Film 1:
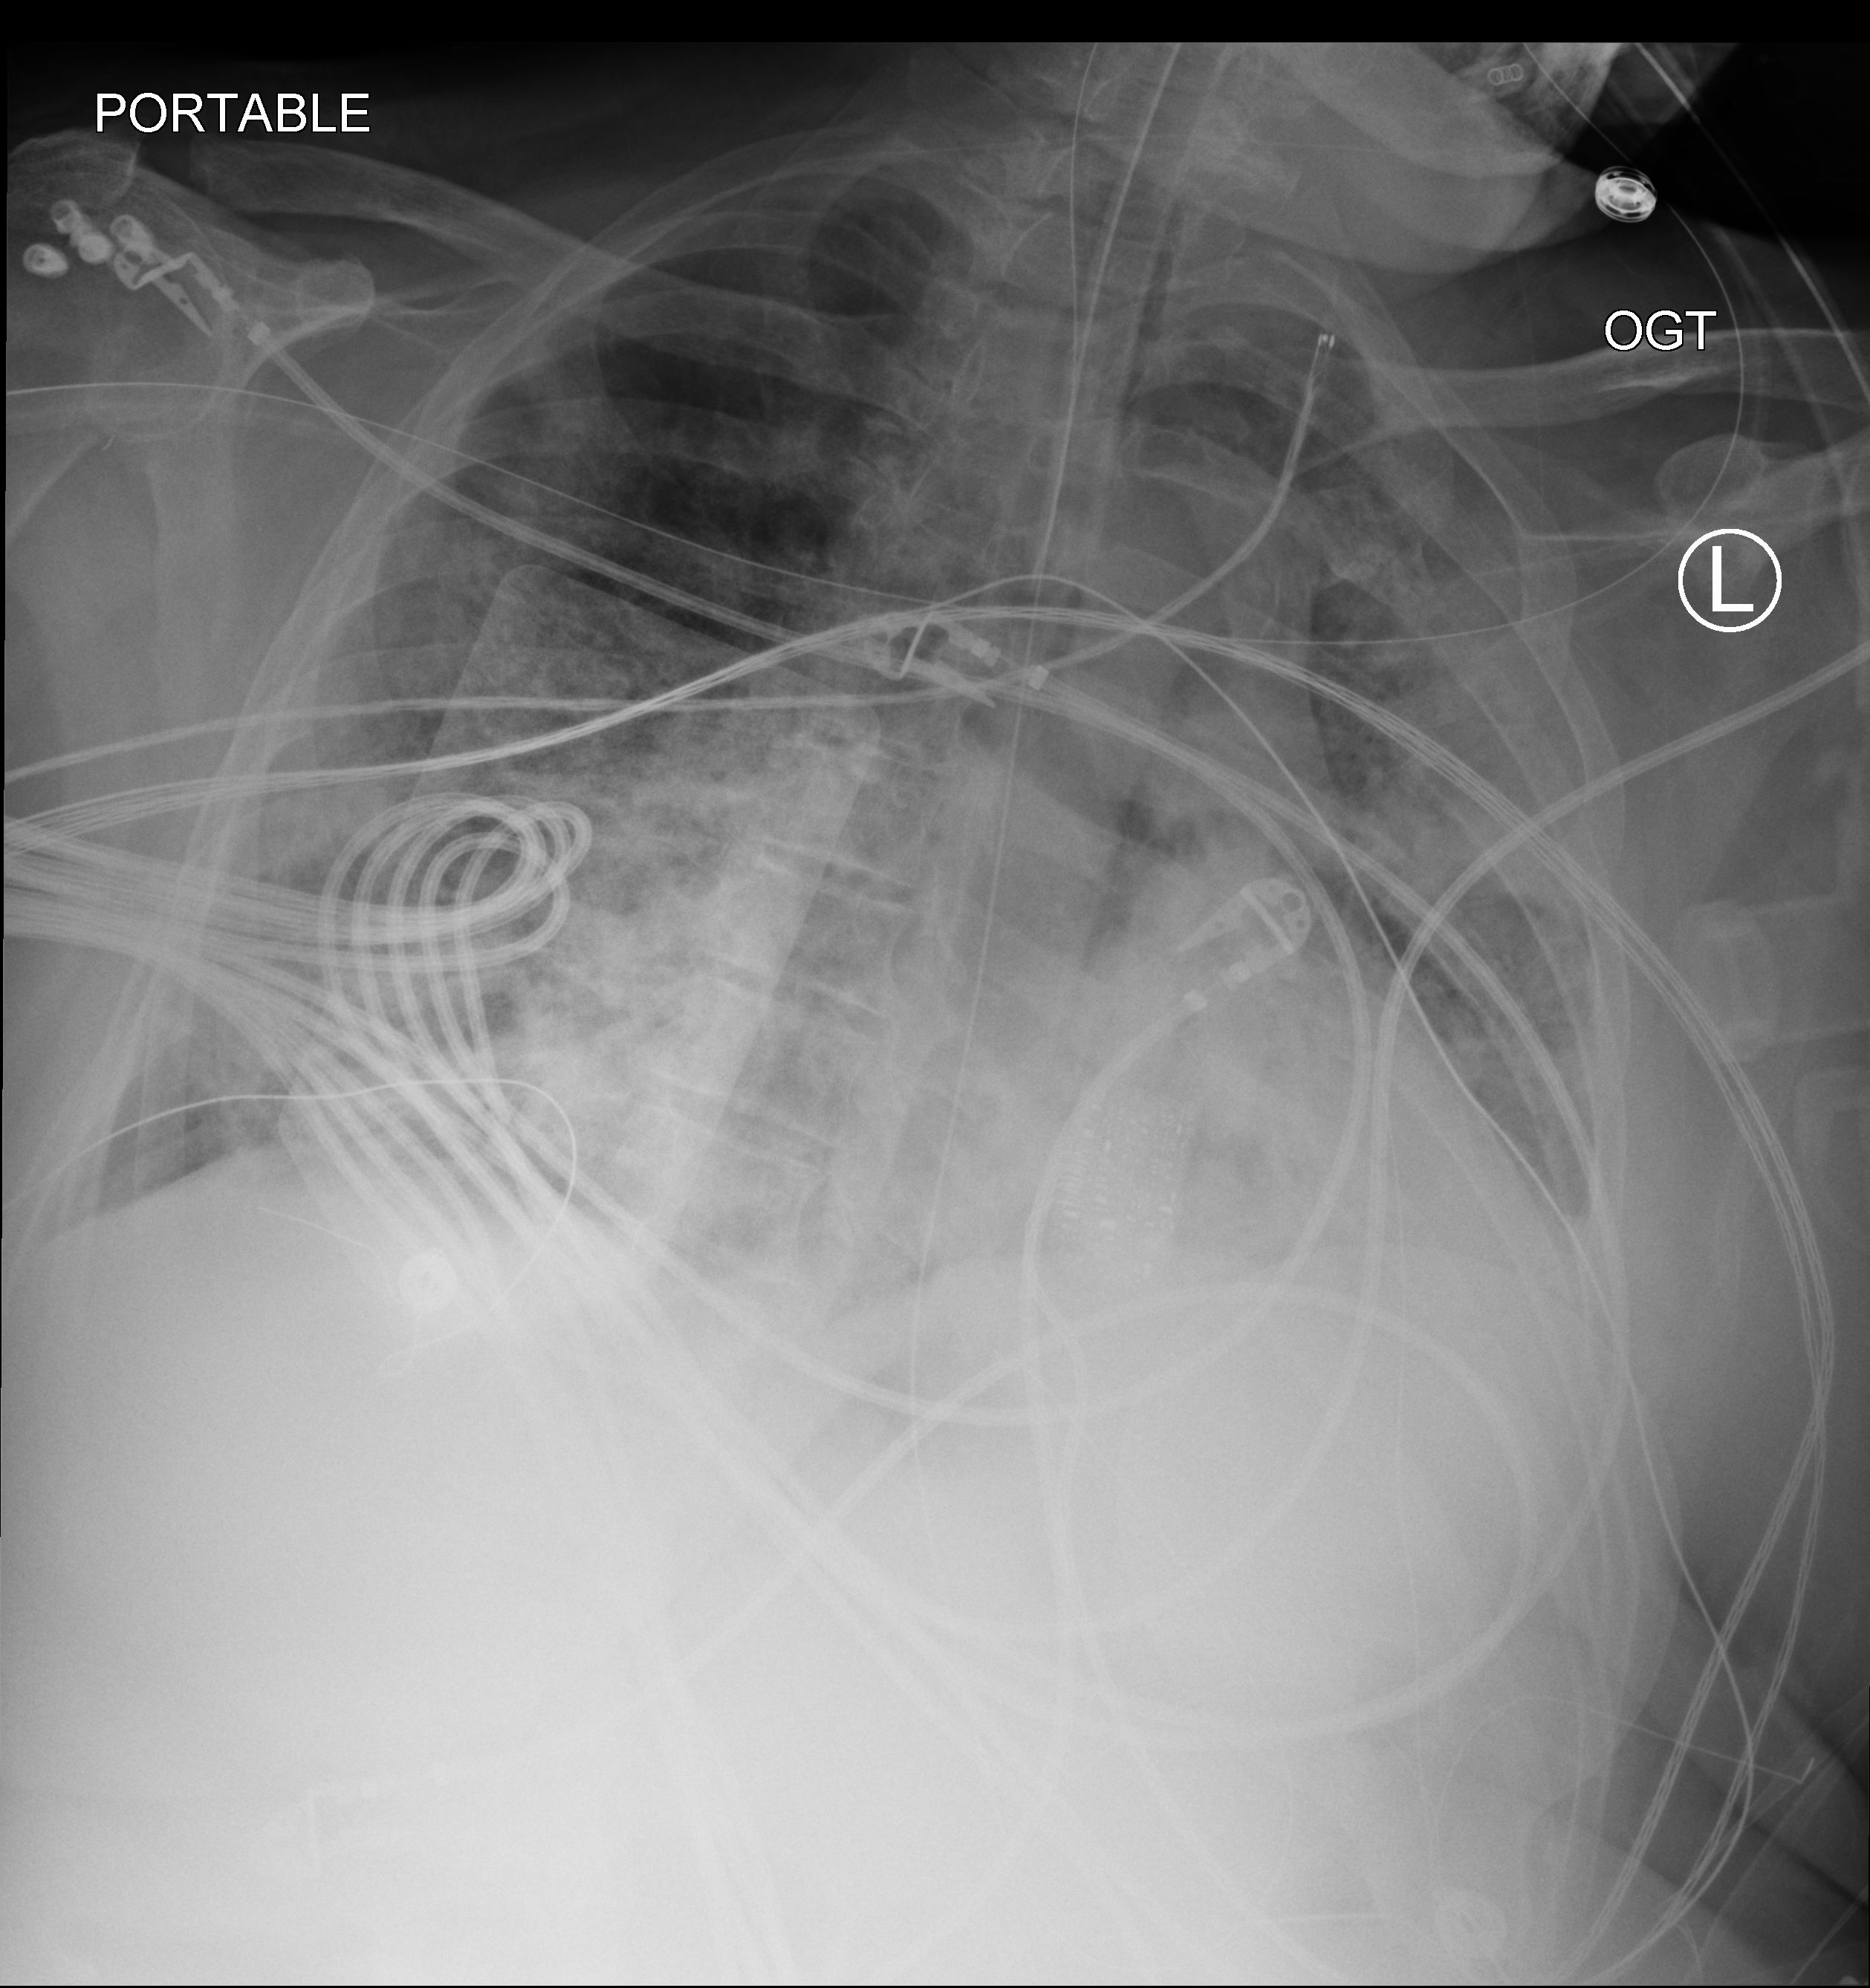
Chest X-ray, frontal view.
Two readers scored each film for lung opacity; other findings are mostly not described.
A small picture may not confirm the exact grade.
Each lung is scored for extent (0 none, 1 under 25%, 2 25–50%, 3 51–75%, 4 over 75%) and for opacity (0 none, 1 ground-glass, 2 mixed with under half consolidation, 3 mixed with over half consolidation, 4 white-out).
Reader 1: extent right 4, left 4 (total 8); opacity right 3, left 3 (total 6).
Reader 2: extent right 4, left 4 (total 8); opacity right 3, left 2 (total 5).
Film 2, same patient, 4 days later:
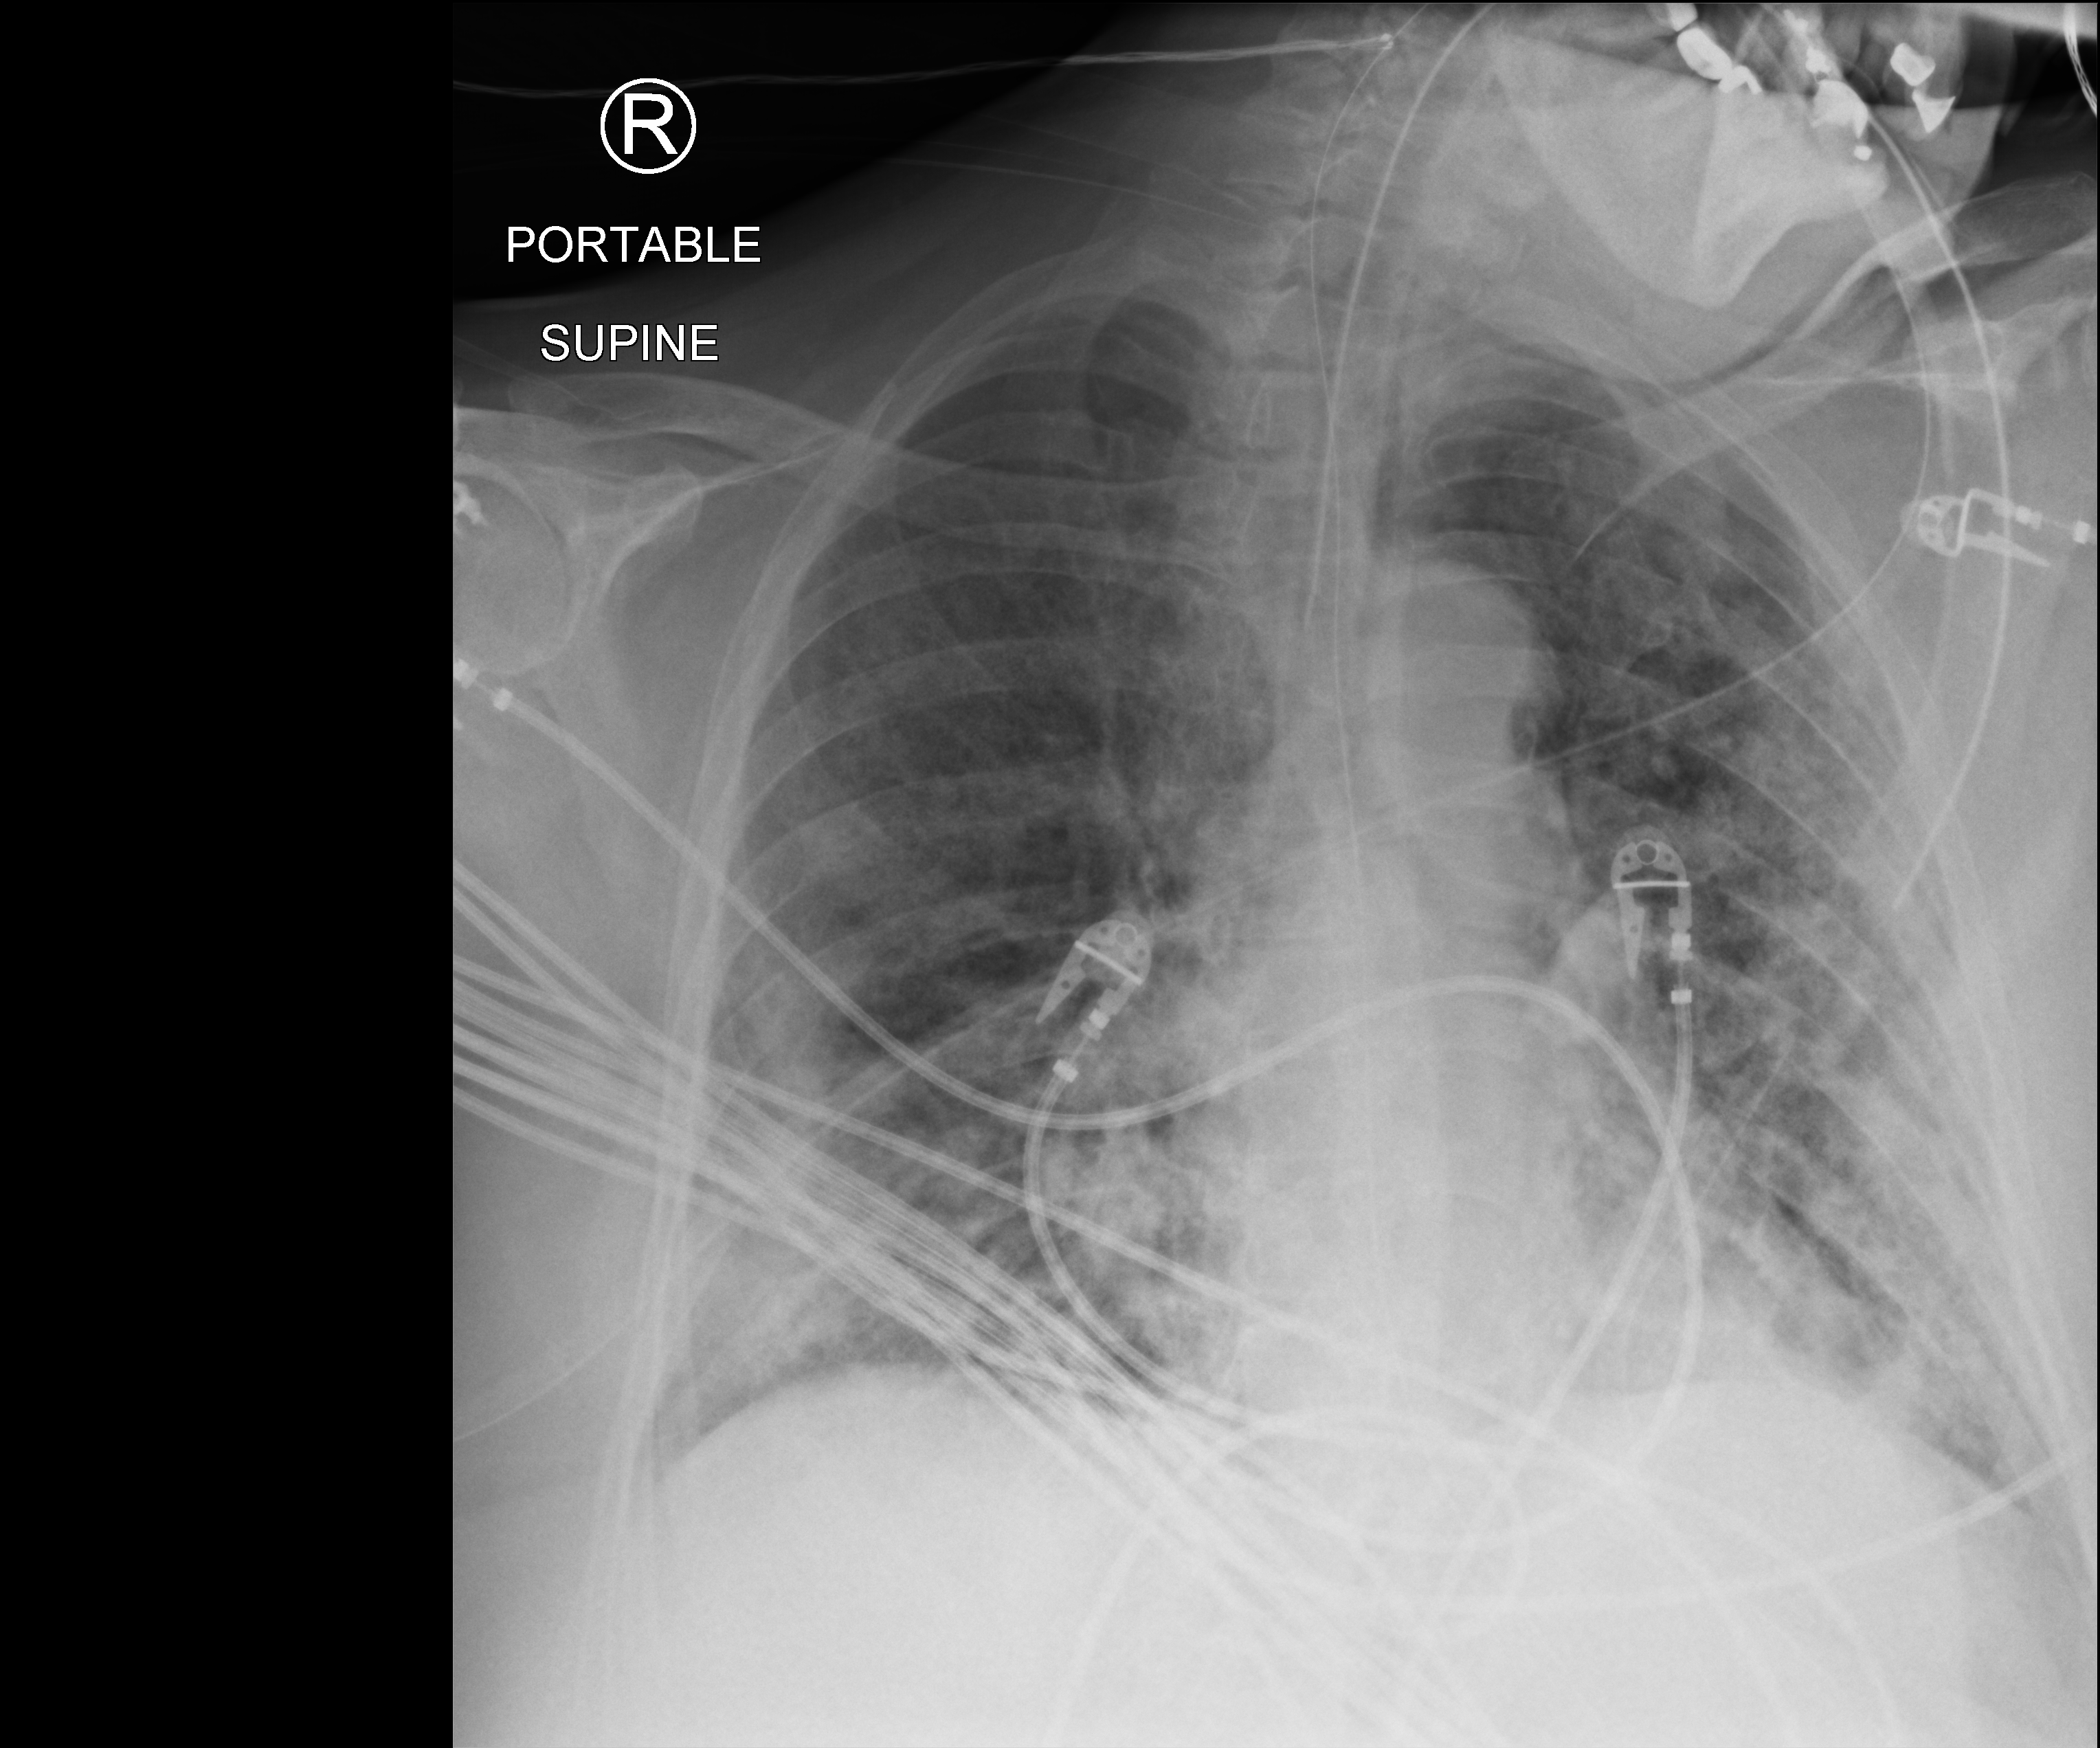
Reader 1: extent right 4, left 4 (total 8); opacity right 2, left 2 (total 4).
Reader 2: extent right 3, left 4 (total 7); opacity right 2, left 2 (total 4).
From the first film to the last, mean total extent fell from 8 to 7.5 of 8.